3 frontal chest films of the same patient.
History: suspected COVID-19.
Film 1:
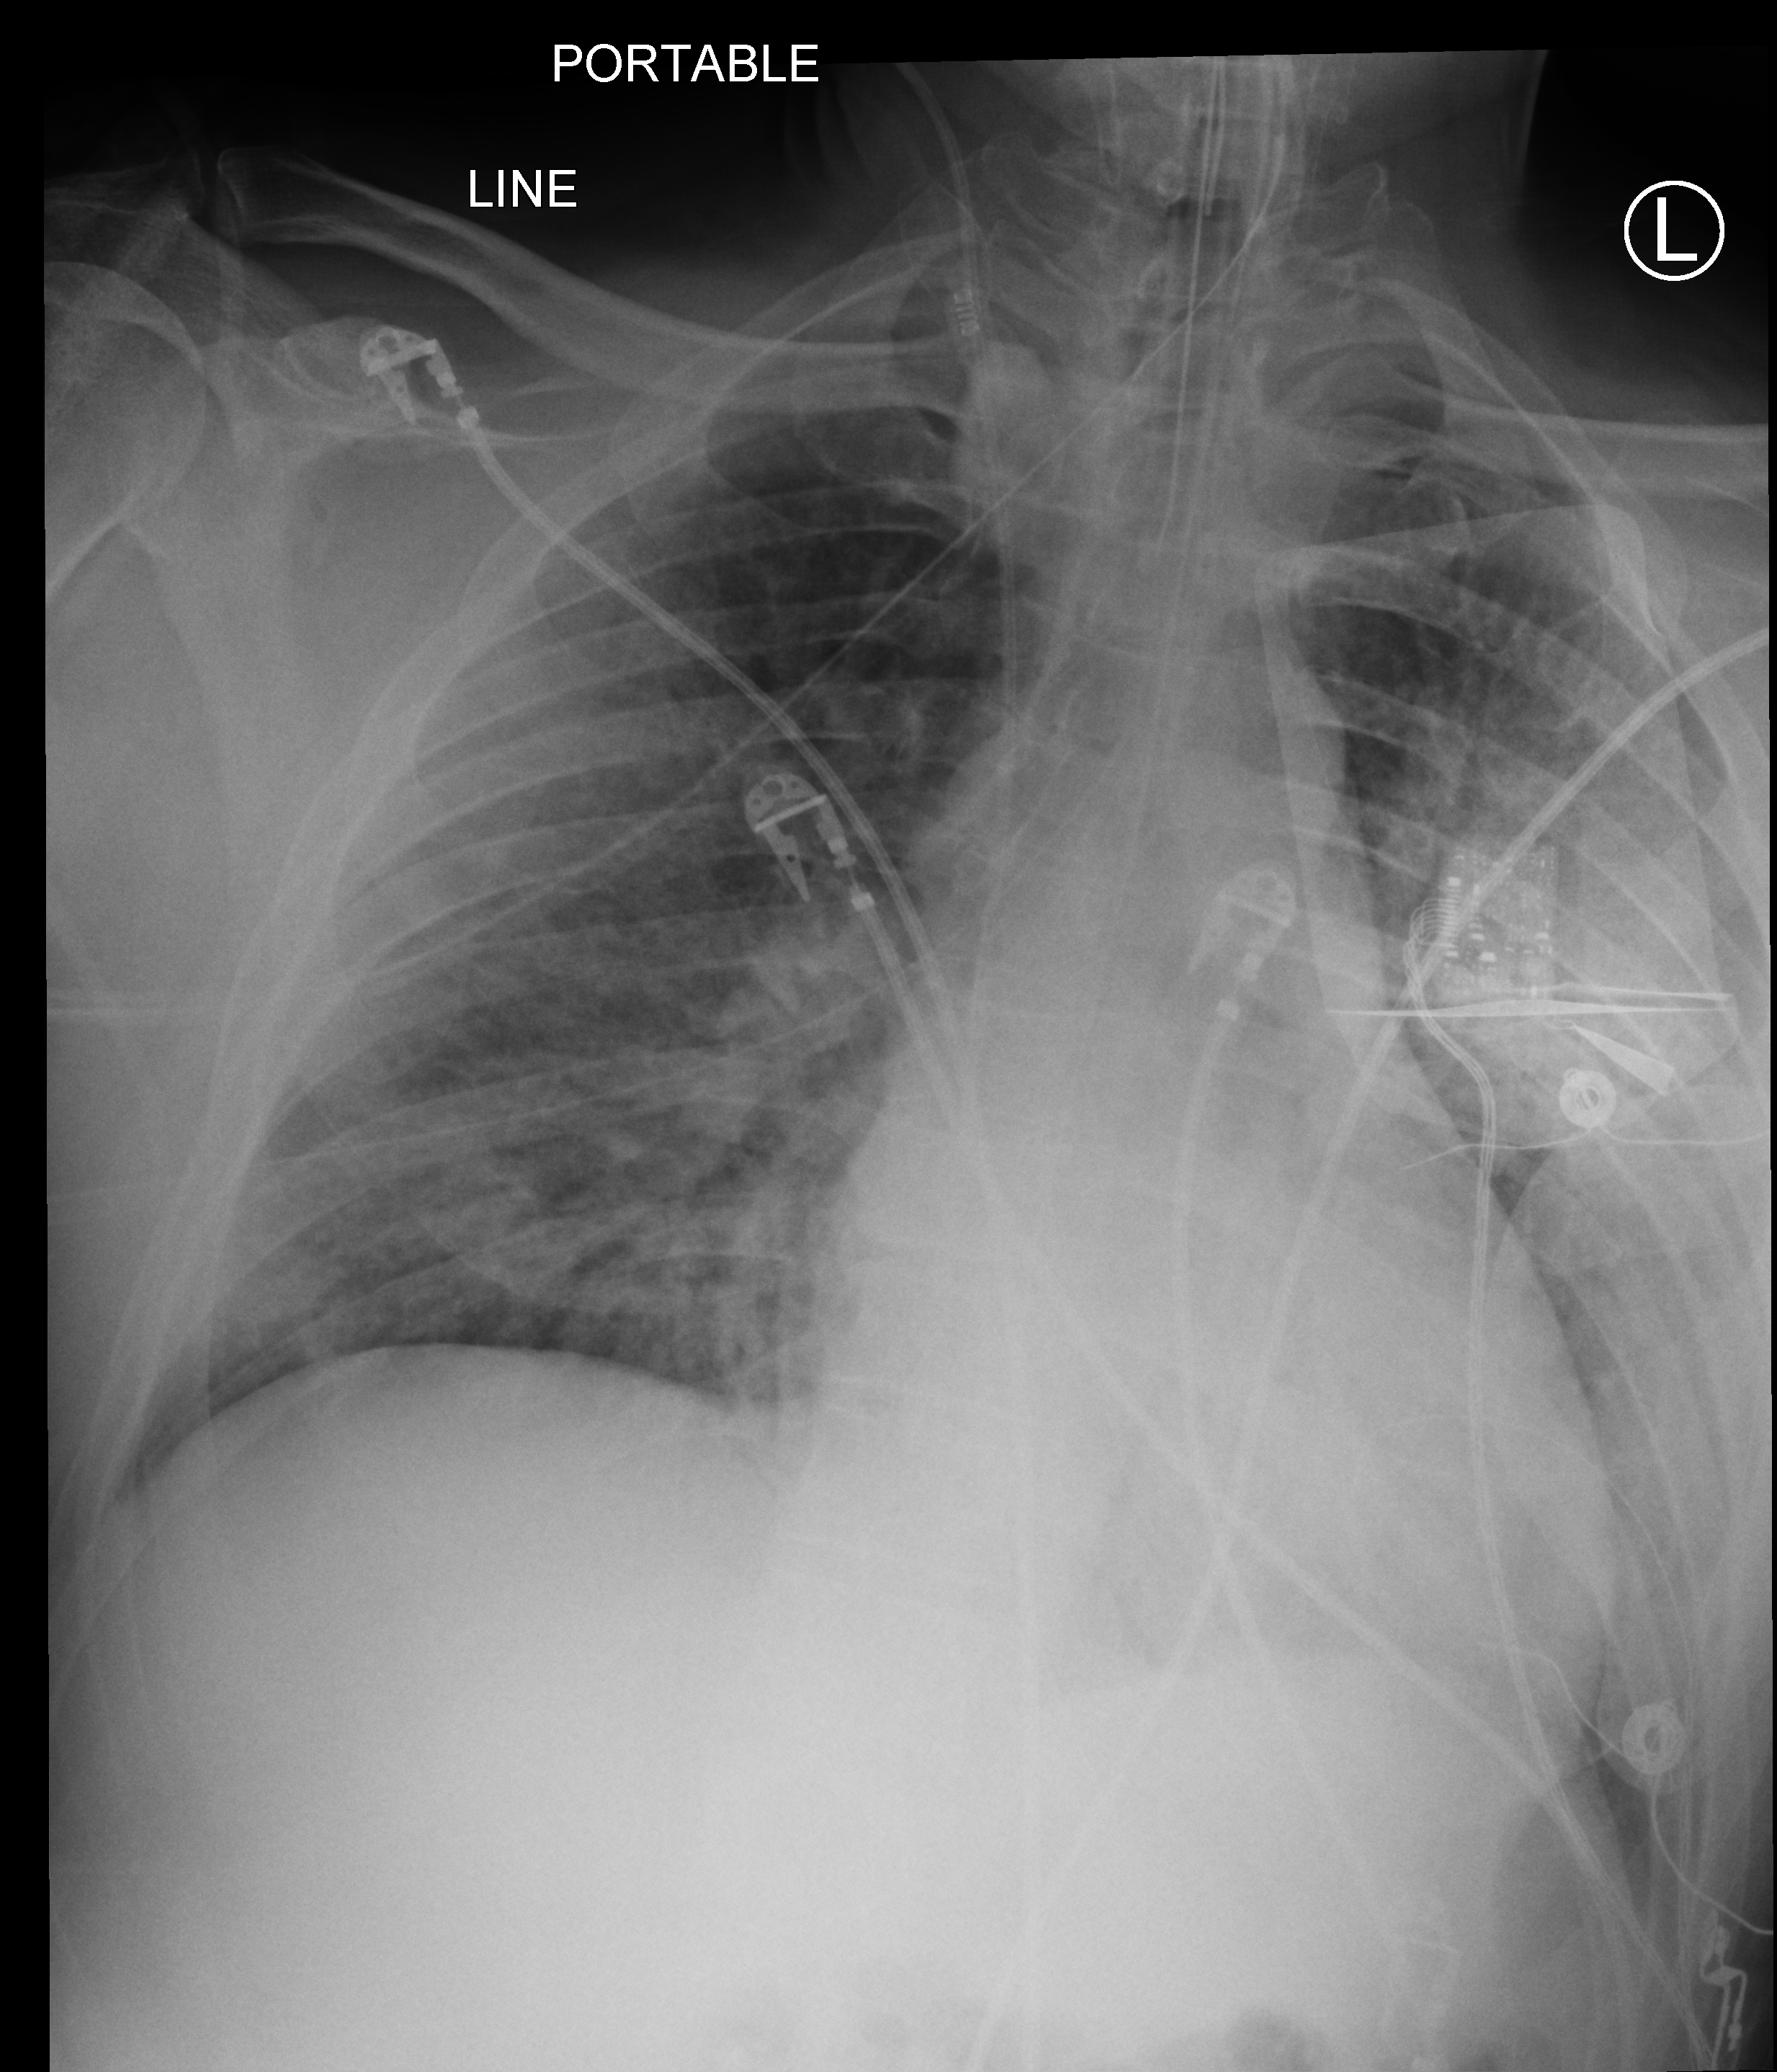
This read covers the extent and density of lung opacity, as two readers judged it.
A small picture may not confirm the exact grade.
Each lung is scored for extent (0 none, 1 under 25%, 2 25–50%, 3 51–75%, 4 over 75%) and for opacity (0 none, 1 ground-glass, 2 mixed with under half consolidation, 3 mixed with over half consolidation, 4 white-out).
{"reads": [{"right_extent": 4, "right_opacity": 2, "left_extent": 4, "left_opacity": 2}, {"right_extent": 3, "right_opacity": 2, "left_extent": 3, "left_opacity": 2}]}
Note: pacer pads present.
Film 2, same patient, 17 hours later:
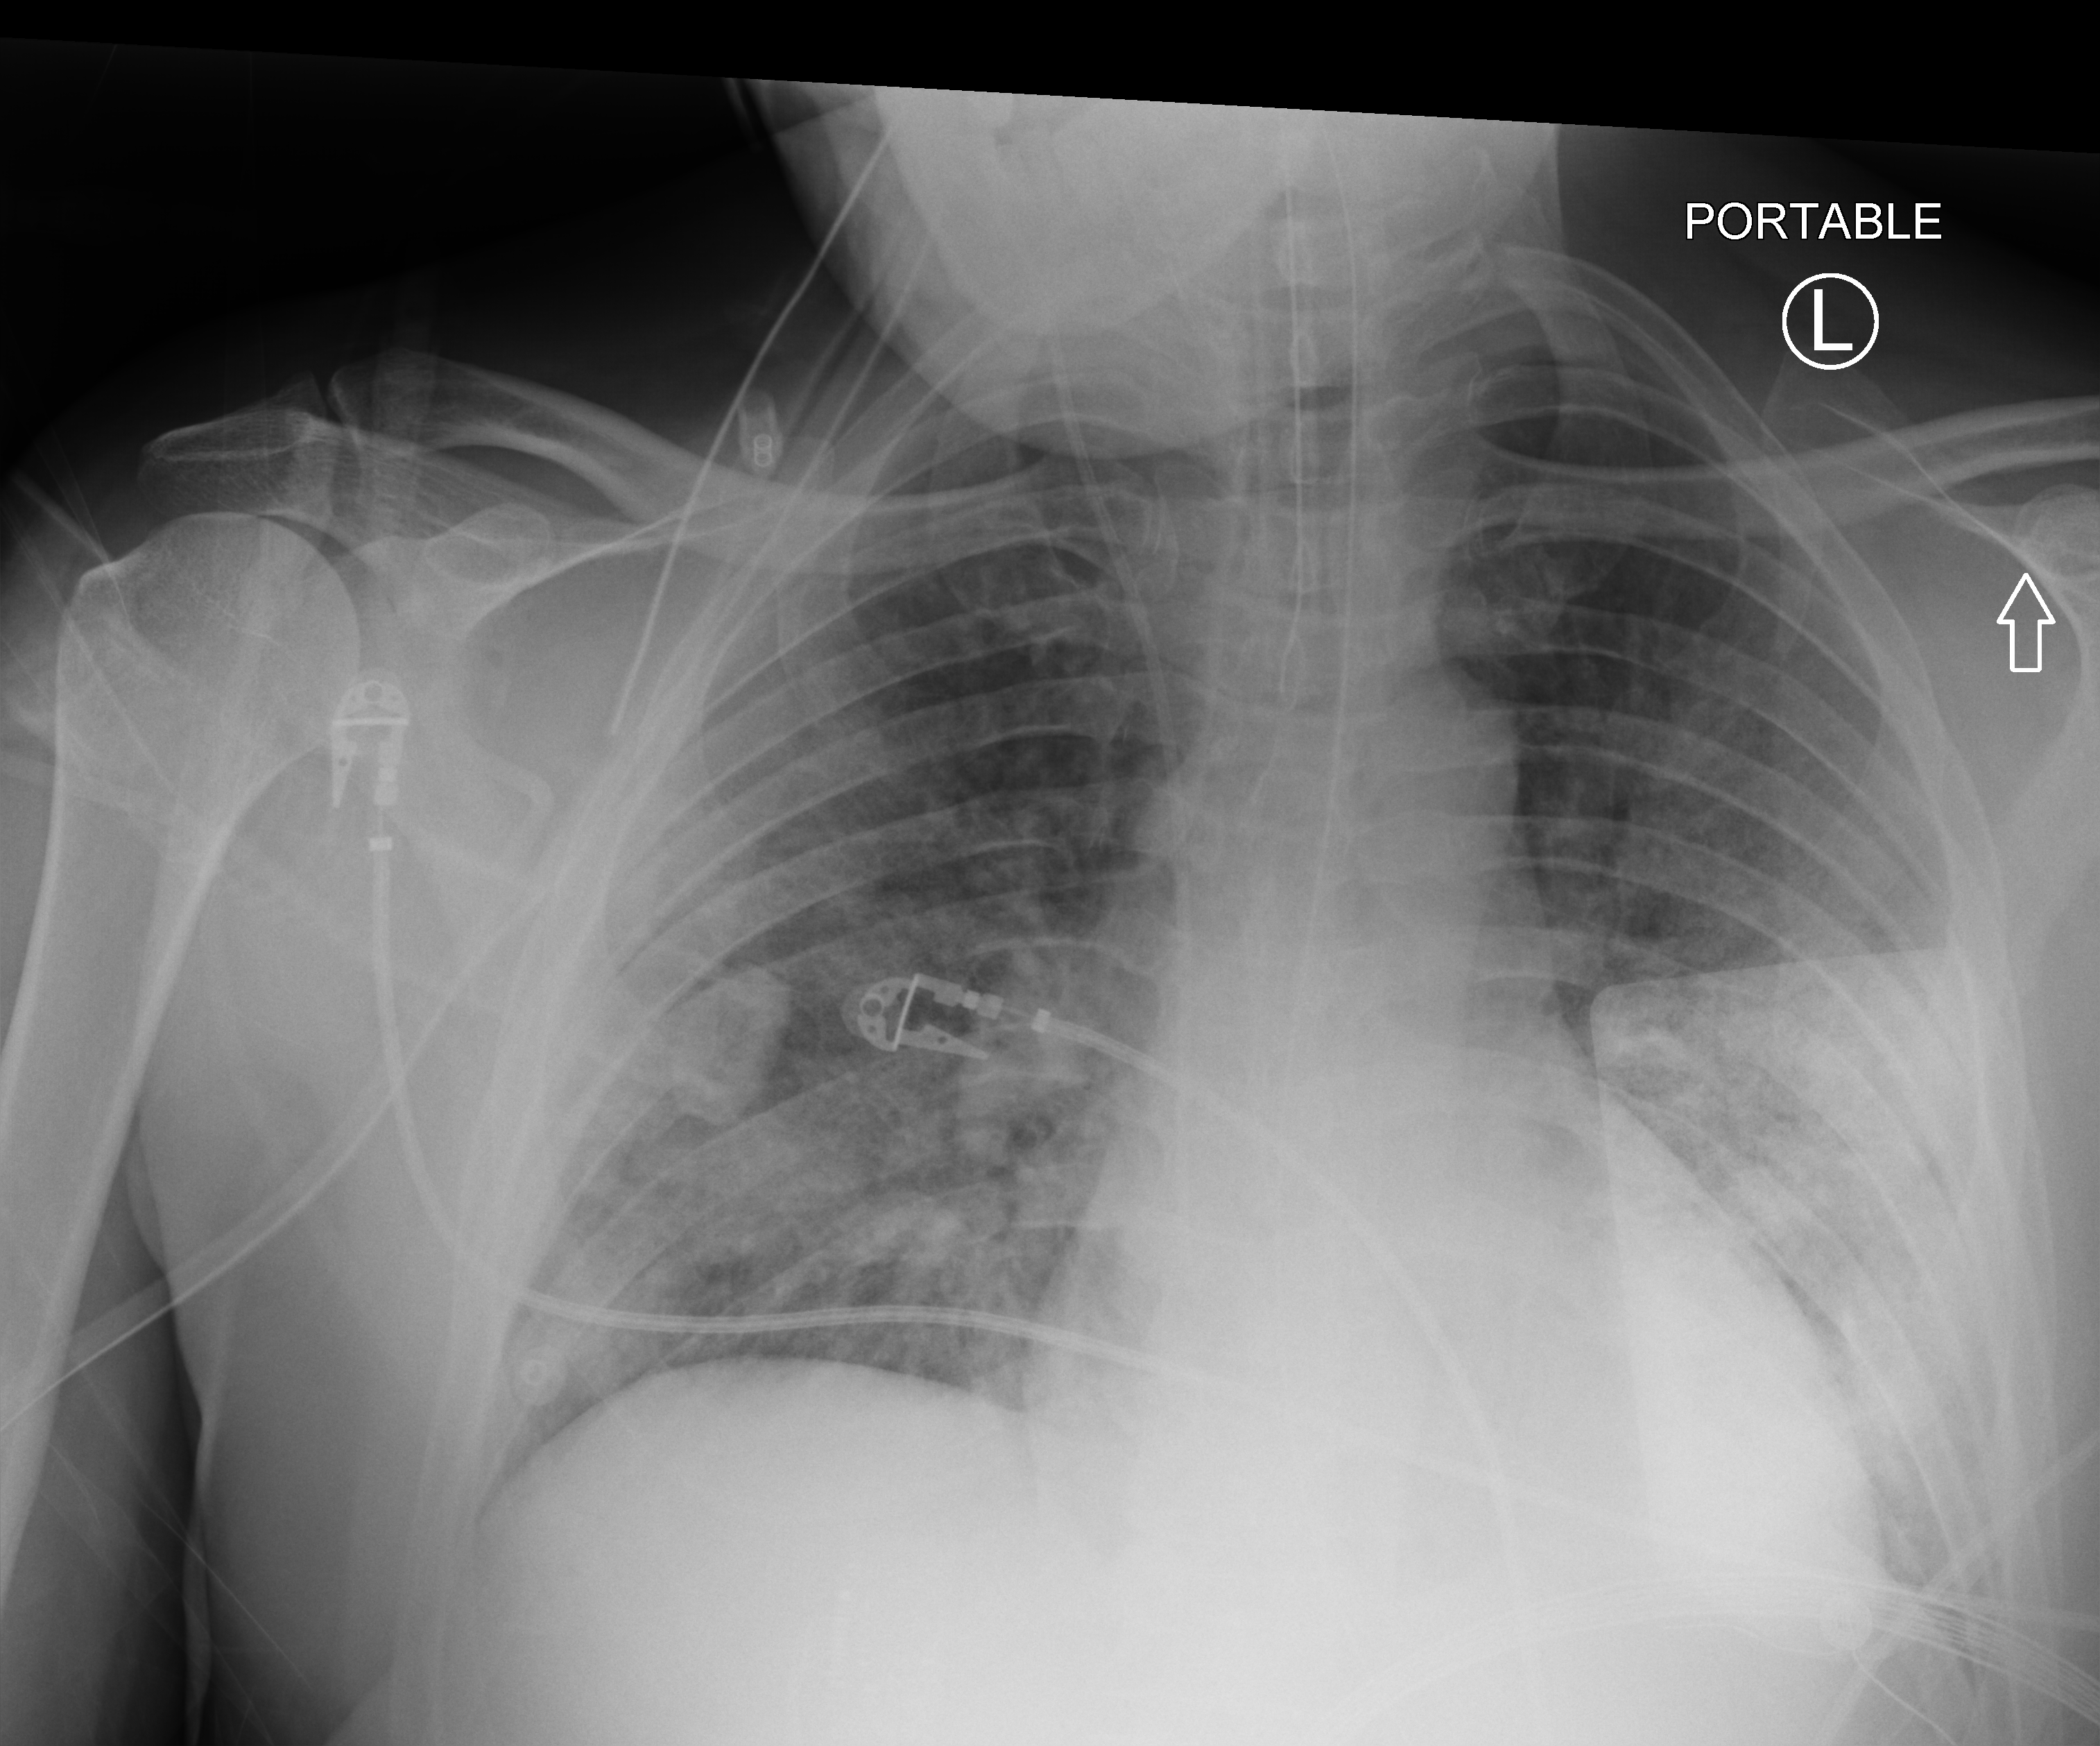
{"reads": [{"right_extent": 4, "right_opacity": 2, "left_extent": 4, "left_opacity": 2}, {"right_extent": 3, "right_opacity": 2, "left_extent": 3, "left_opacity": 2}]}
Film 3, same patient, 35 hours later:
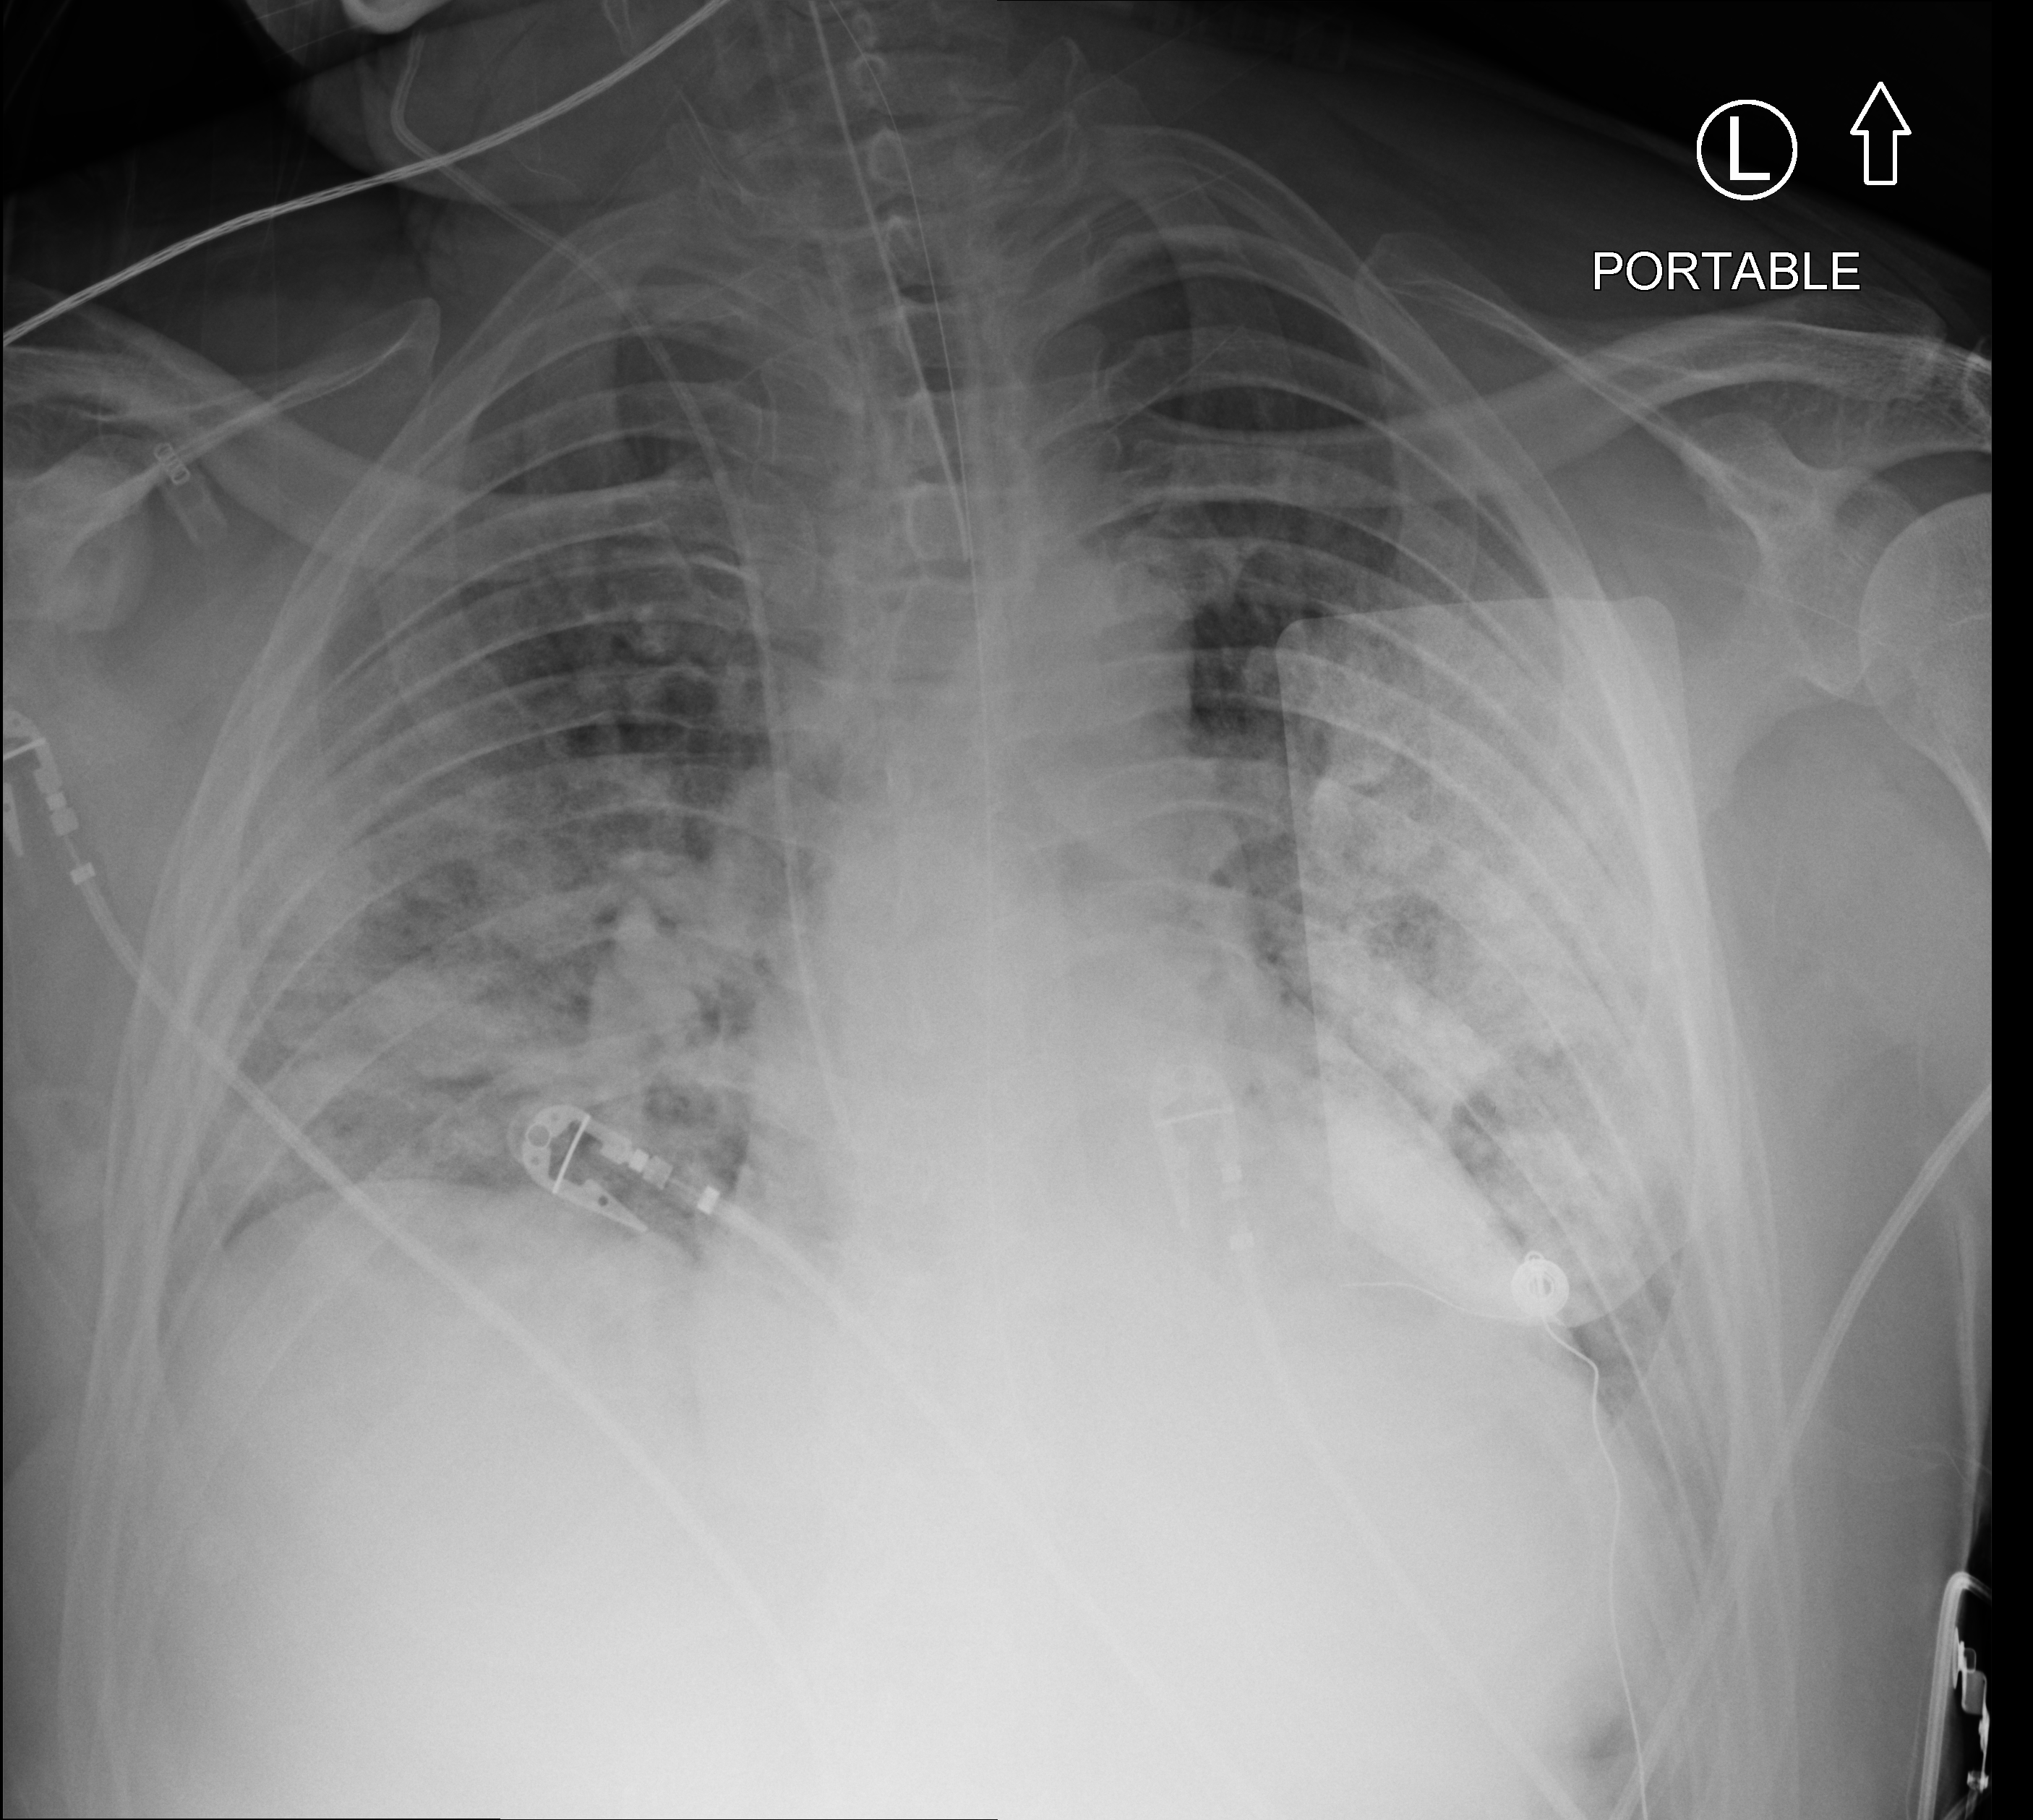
{"reads": [{"right_extent": 4, "right_opacity": 3, "left_extent": 4, "left_opacity": 3}, {"right_extent": 3, "right_opacity": 3, "left_extent": 3, "left_opacity": 3}]}
The first and last films have the same mean total extent, 7 of 8.